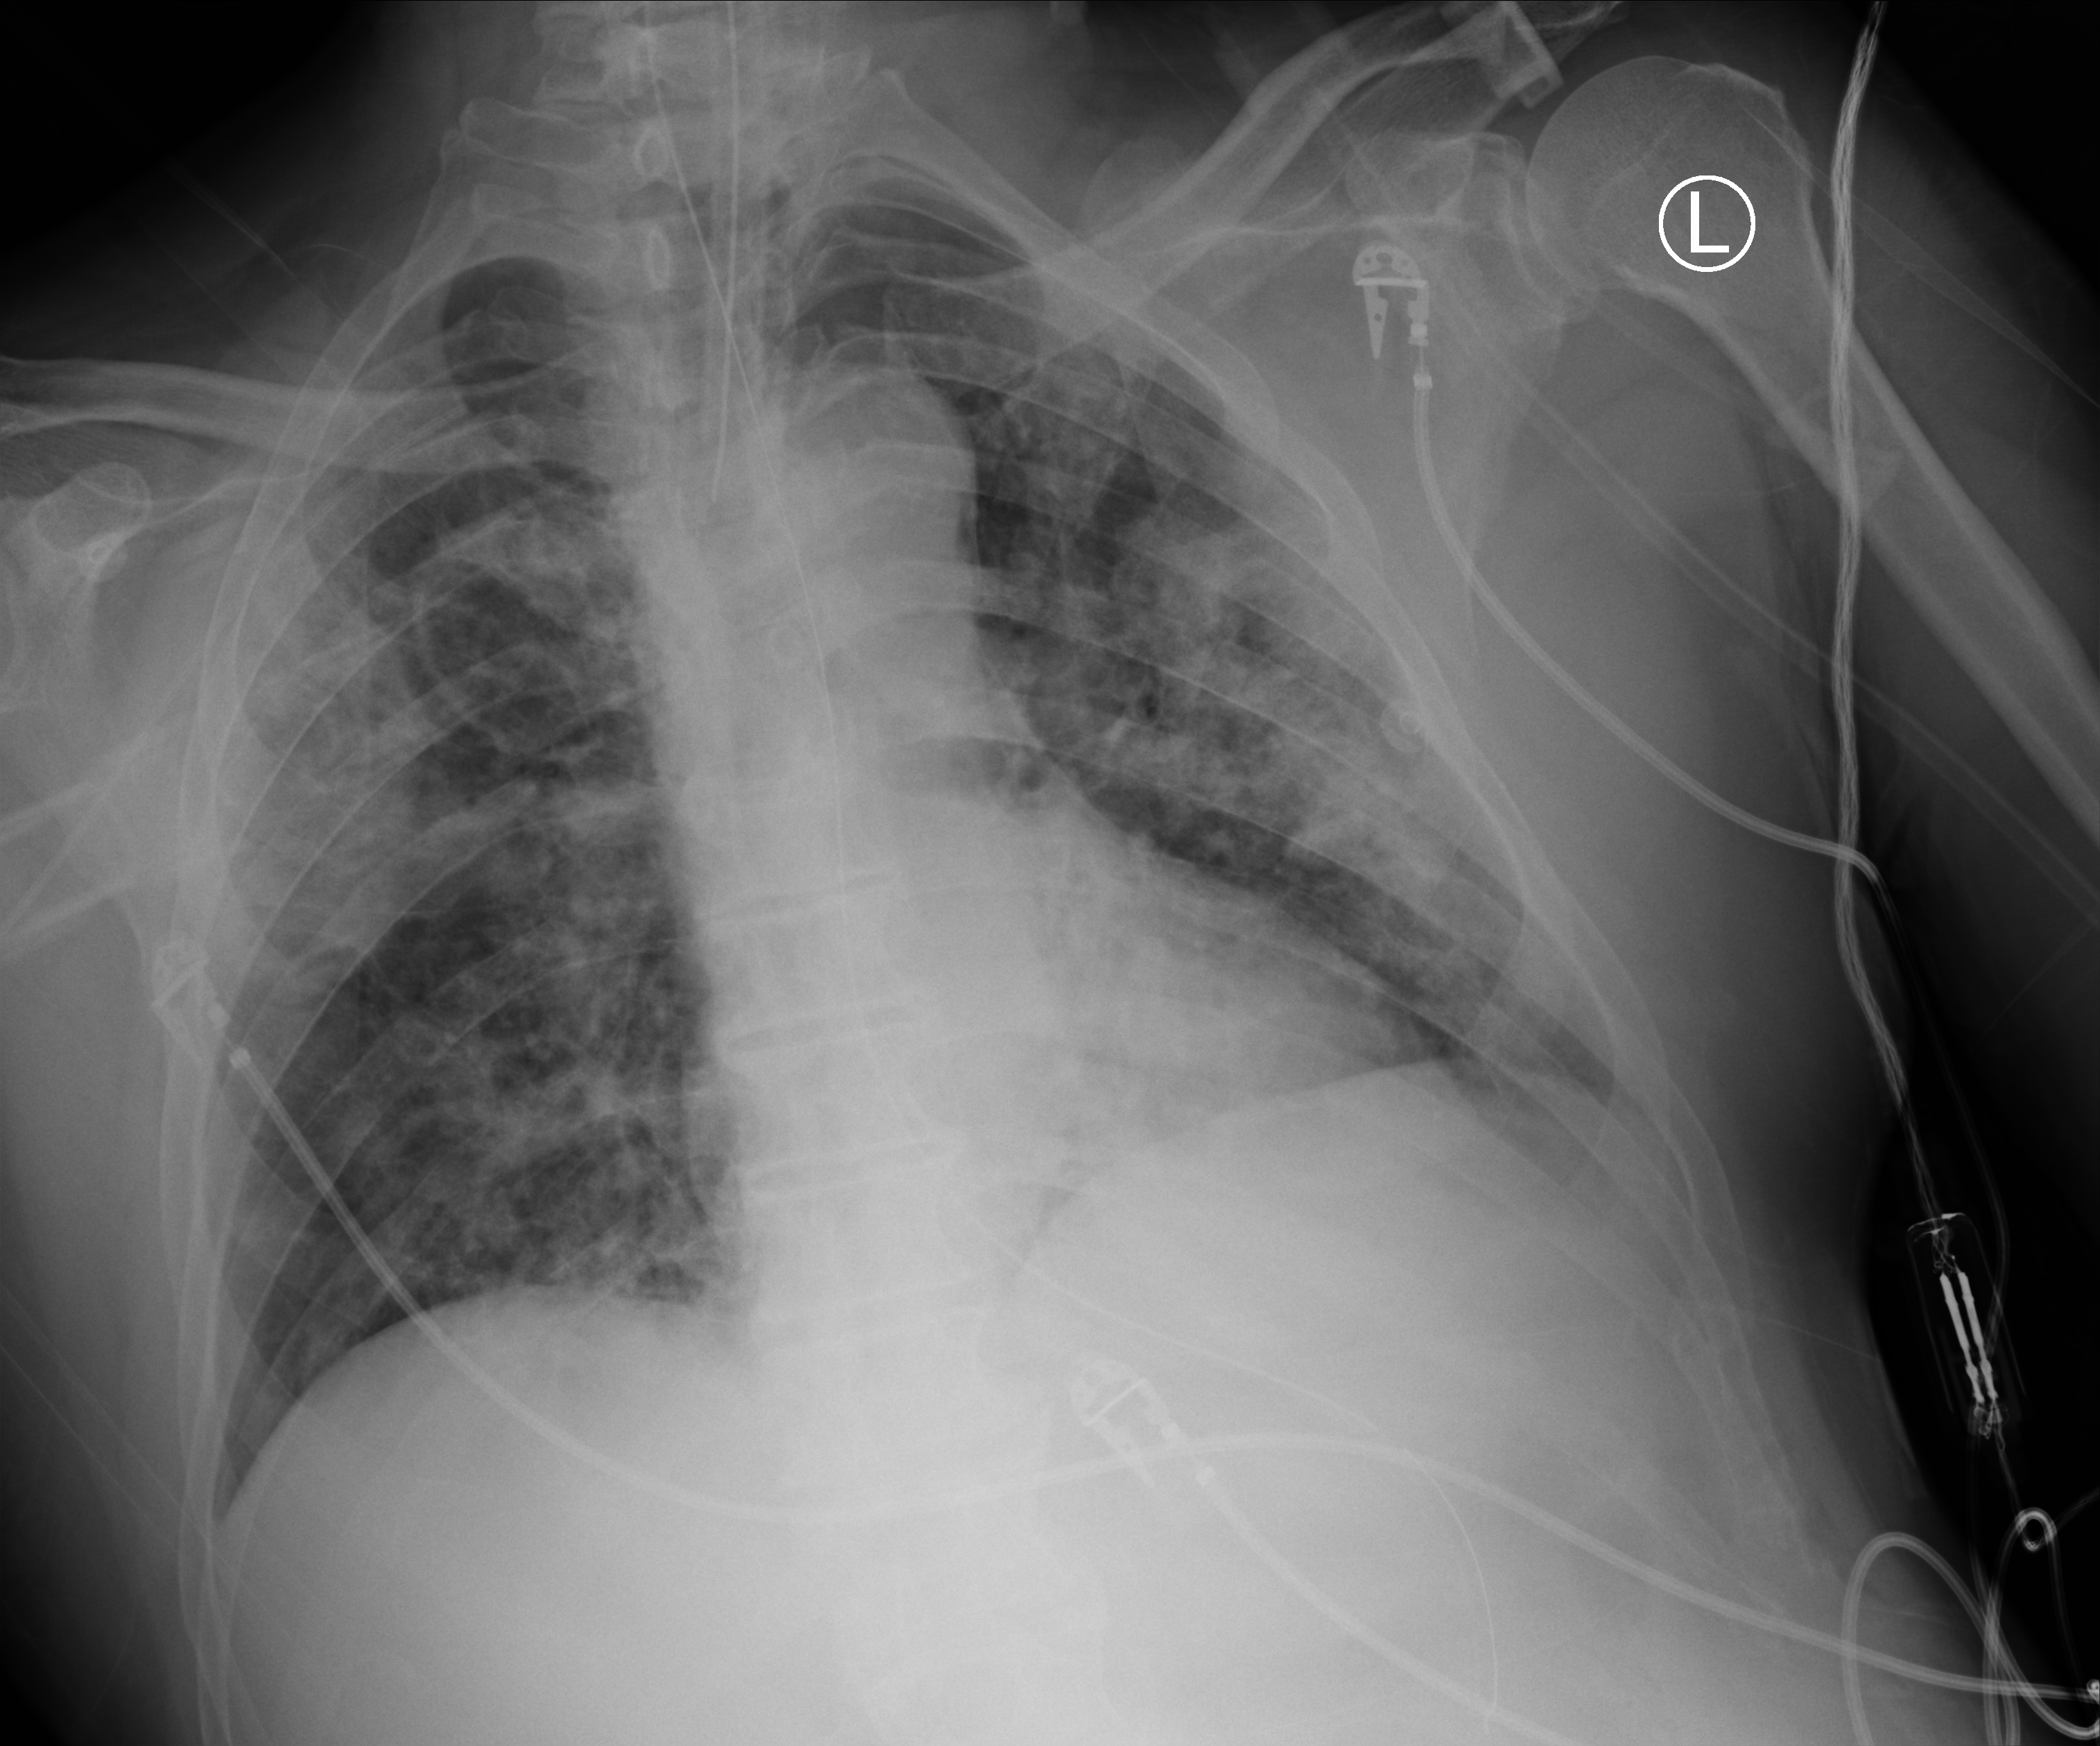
Frontal chest film.
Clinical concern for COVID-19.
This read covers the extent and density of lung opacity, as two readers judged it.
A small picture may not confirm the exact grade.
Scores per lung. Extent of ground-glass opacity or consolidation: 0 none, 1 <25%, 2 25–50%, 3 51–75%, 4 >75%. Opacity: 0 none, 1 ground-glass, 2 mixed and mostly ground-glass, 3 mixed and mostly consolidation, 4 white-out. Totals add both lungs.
Reader 1: extent right 3, left 4 (total 7); opacity right 2, left 3 (total 5).
Reader 2: extent right 3, left 3 (total 6); opacity right 3, left 3 (total 6).